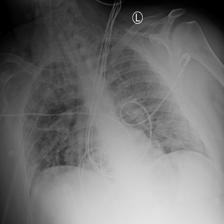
Frontal chest radiograph.
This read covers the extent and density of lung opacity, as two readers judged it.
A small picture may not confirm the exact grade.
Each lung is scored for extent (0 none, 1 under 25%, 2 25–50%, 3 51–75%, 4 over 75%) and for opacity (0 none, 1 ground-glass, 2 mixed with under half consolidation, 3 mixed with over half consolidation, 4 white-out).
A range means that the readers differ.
Right lung extent 4, opacity 3; left lung extent 4, opacity 2. Mean totals: extent 8 of 8, opacity 5 of 8.